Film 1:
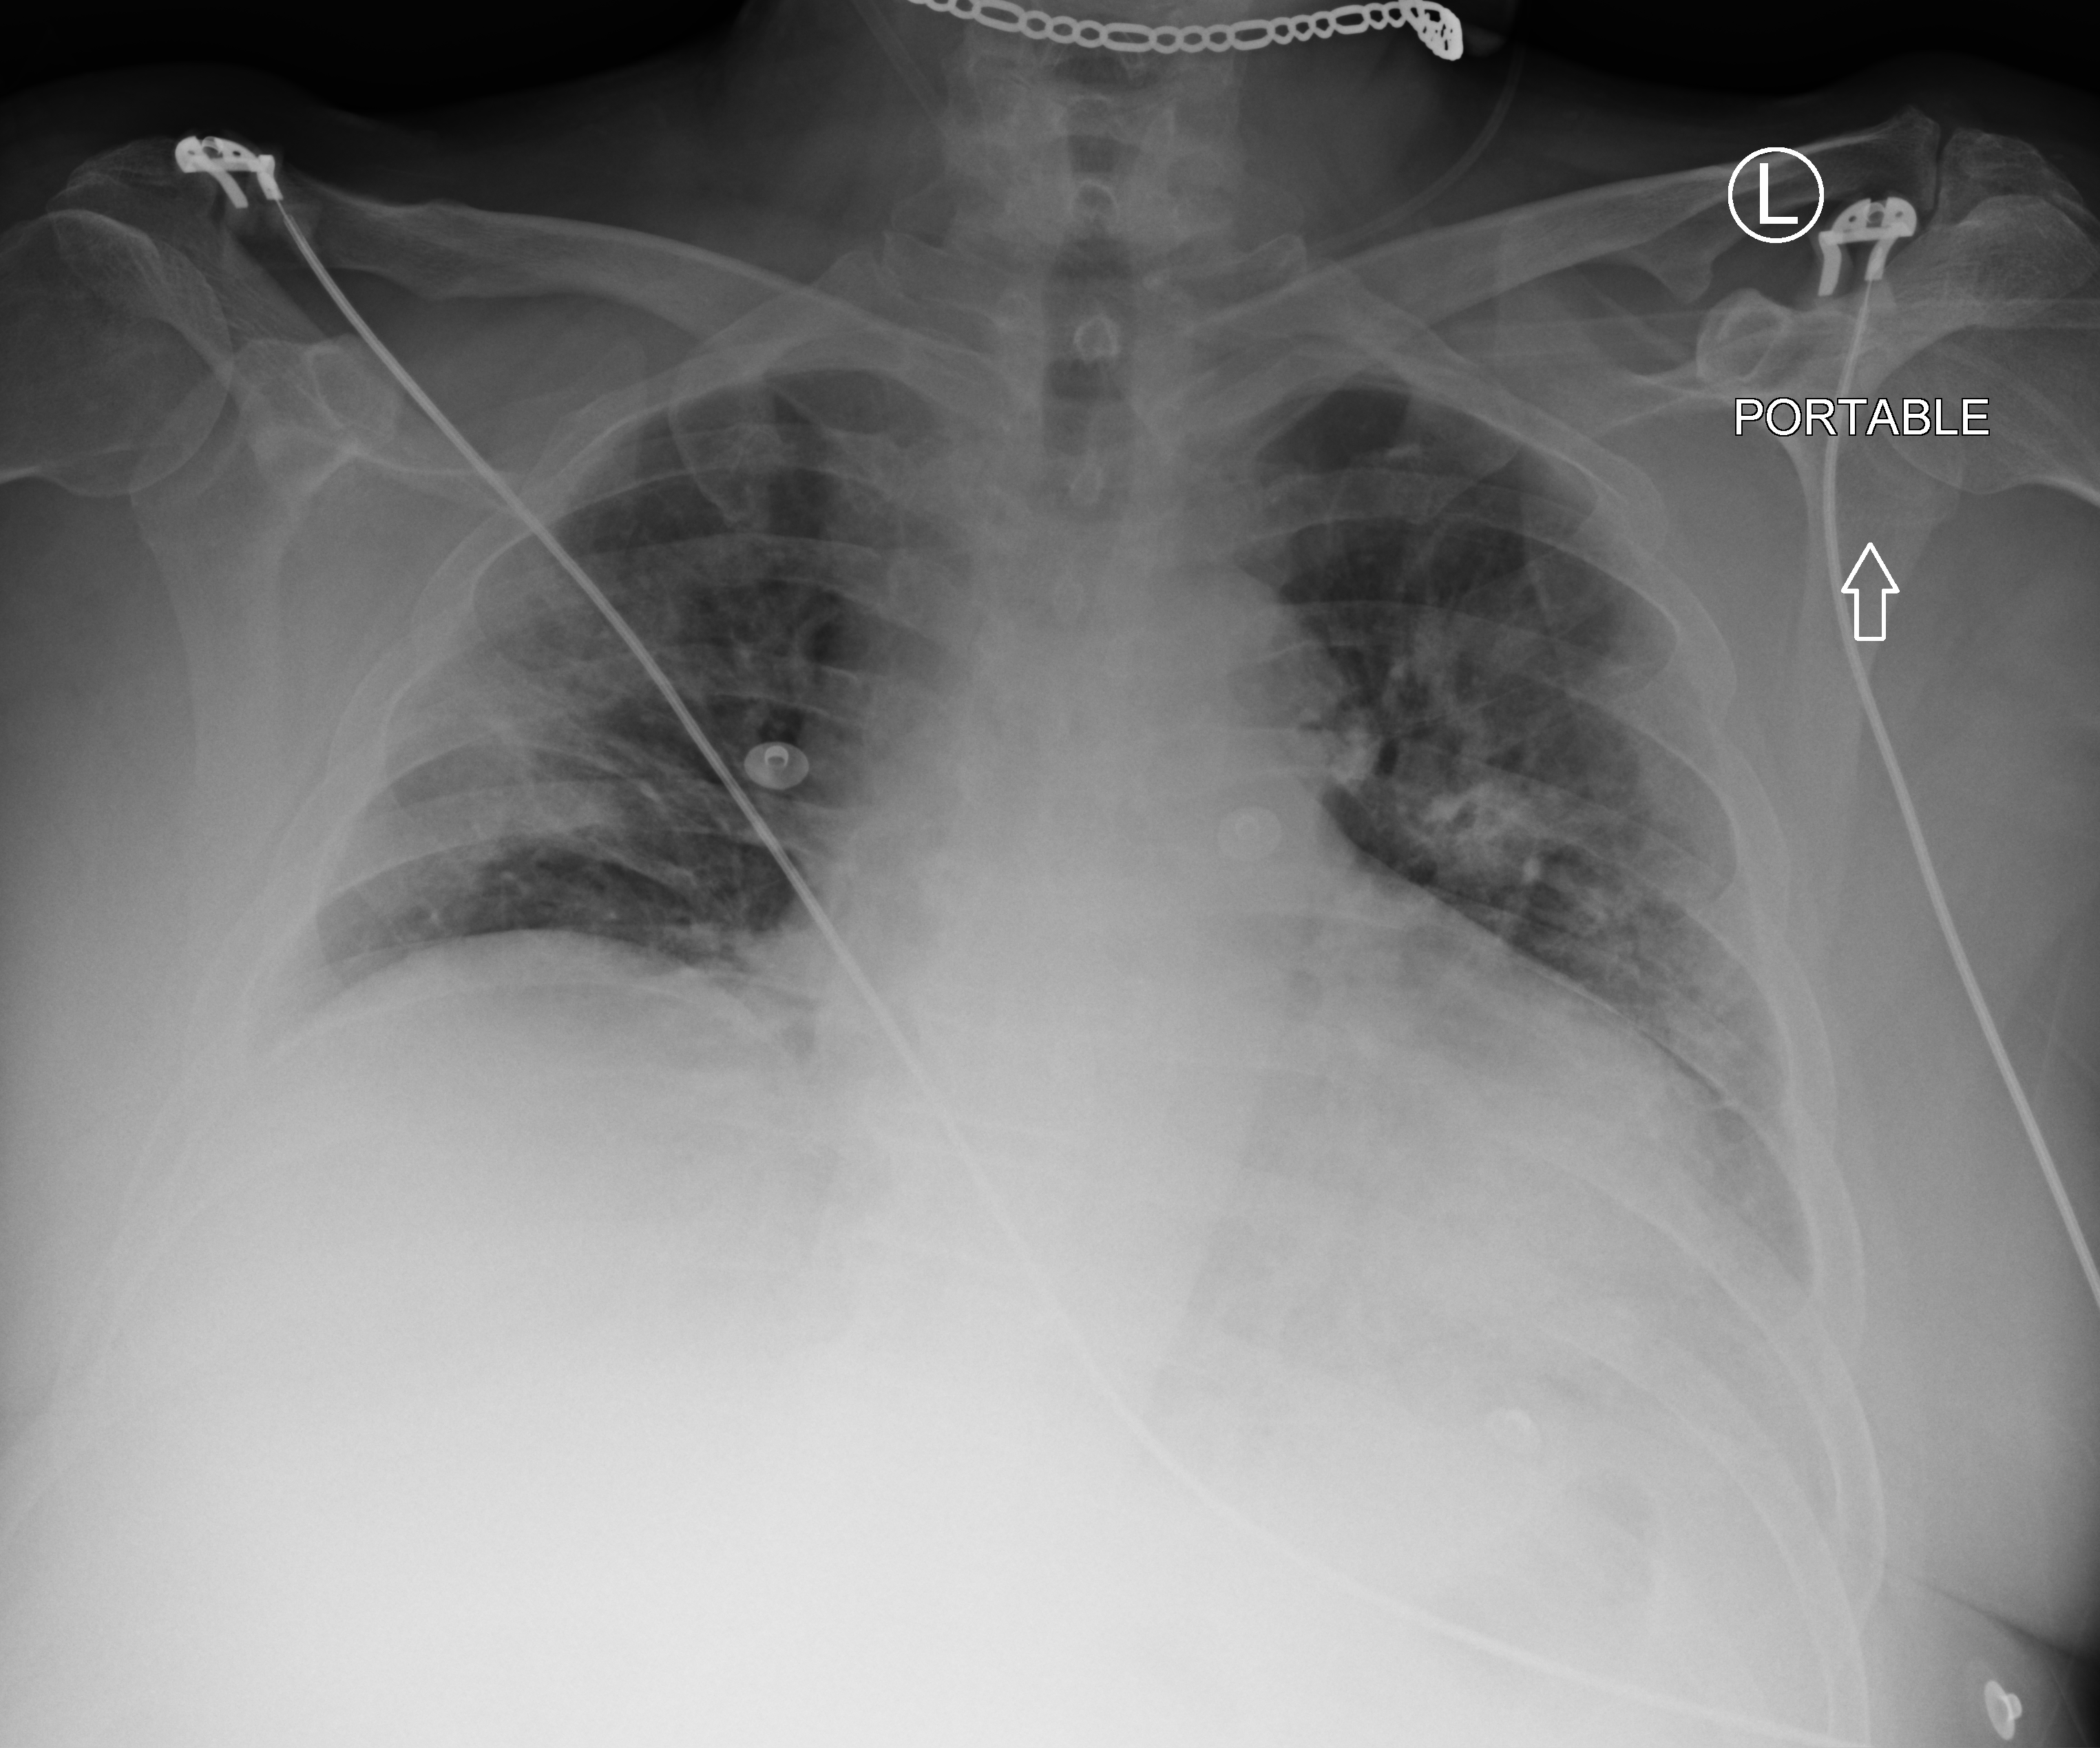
Frontal chest film.
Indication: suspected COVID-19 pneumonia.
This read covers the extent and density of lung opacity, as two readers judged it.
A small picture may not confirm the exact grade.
Right lung: mixed opacity, mostly ground-glass, involving 25–50%. Left lung: mixed opacity, mostly ground-glass, involving 51–75%.
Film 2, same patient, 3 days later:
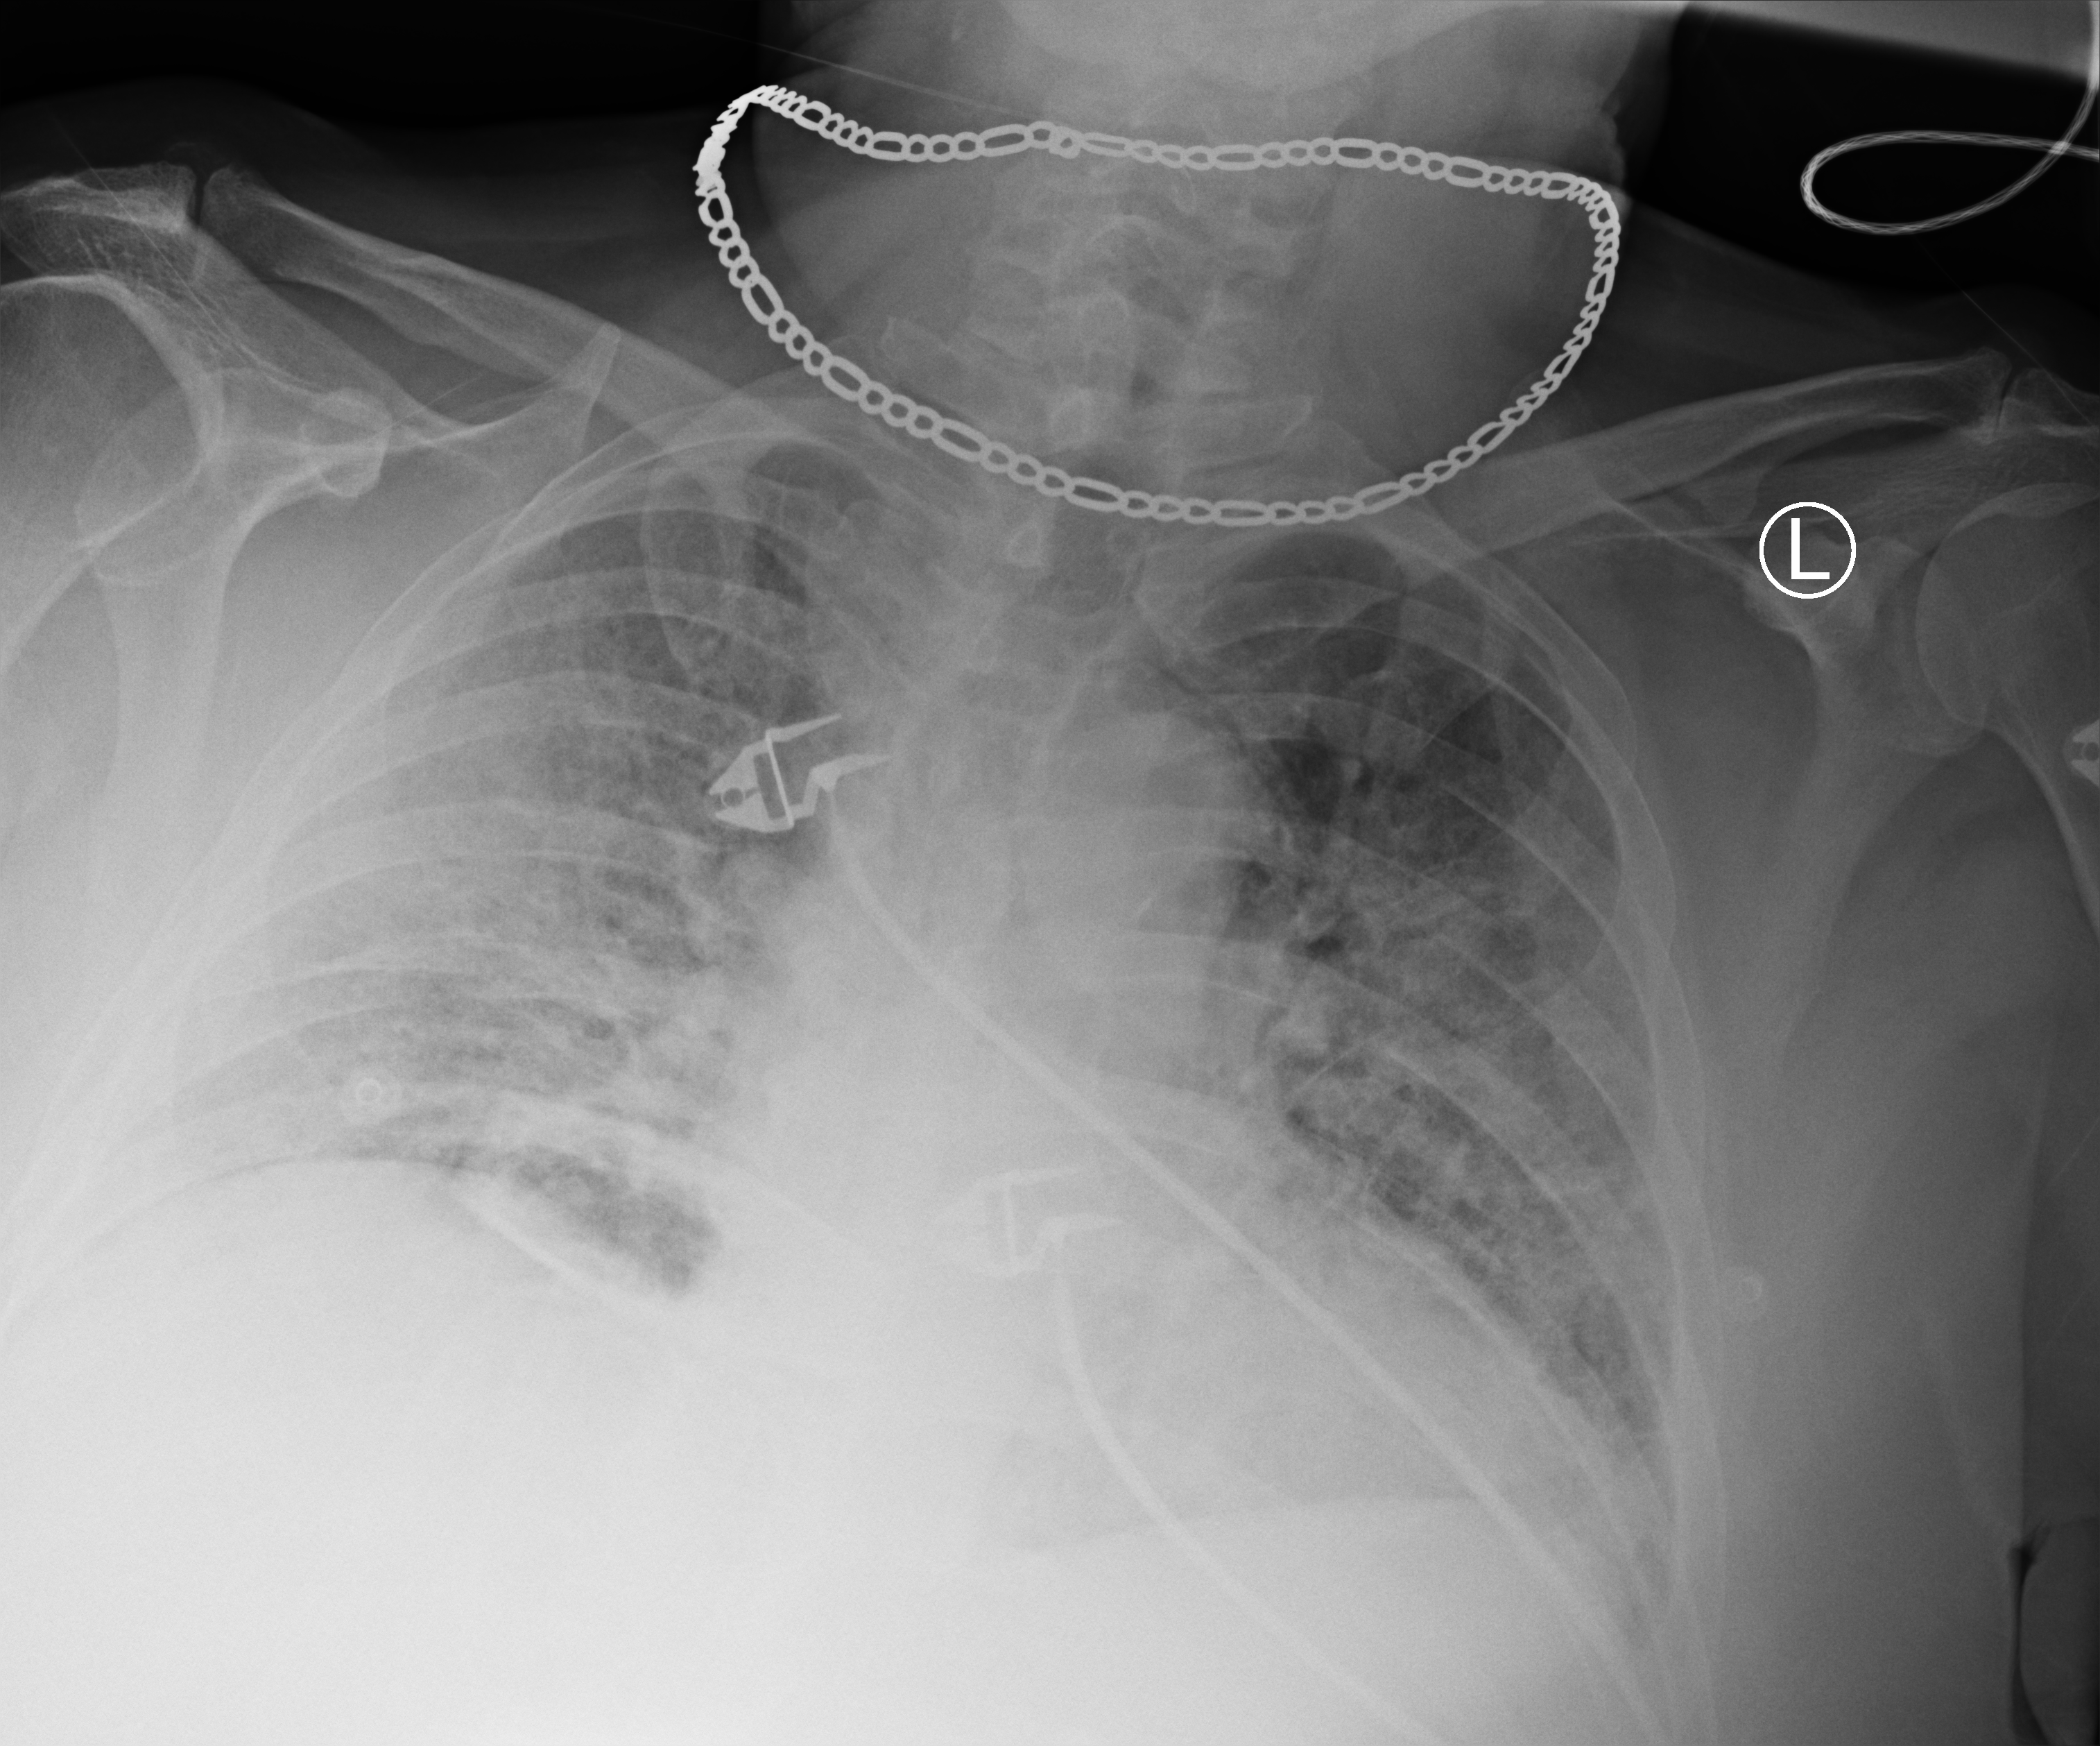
Right lung: mixed opacity, mostly consolidation, involving over 75%. Left lung: mixed opacity, mostly consolidation, involving 51–100% (readers differ).
From the first film to the last, mean total extent rose from 5 to 7.5 of 8.